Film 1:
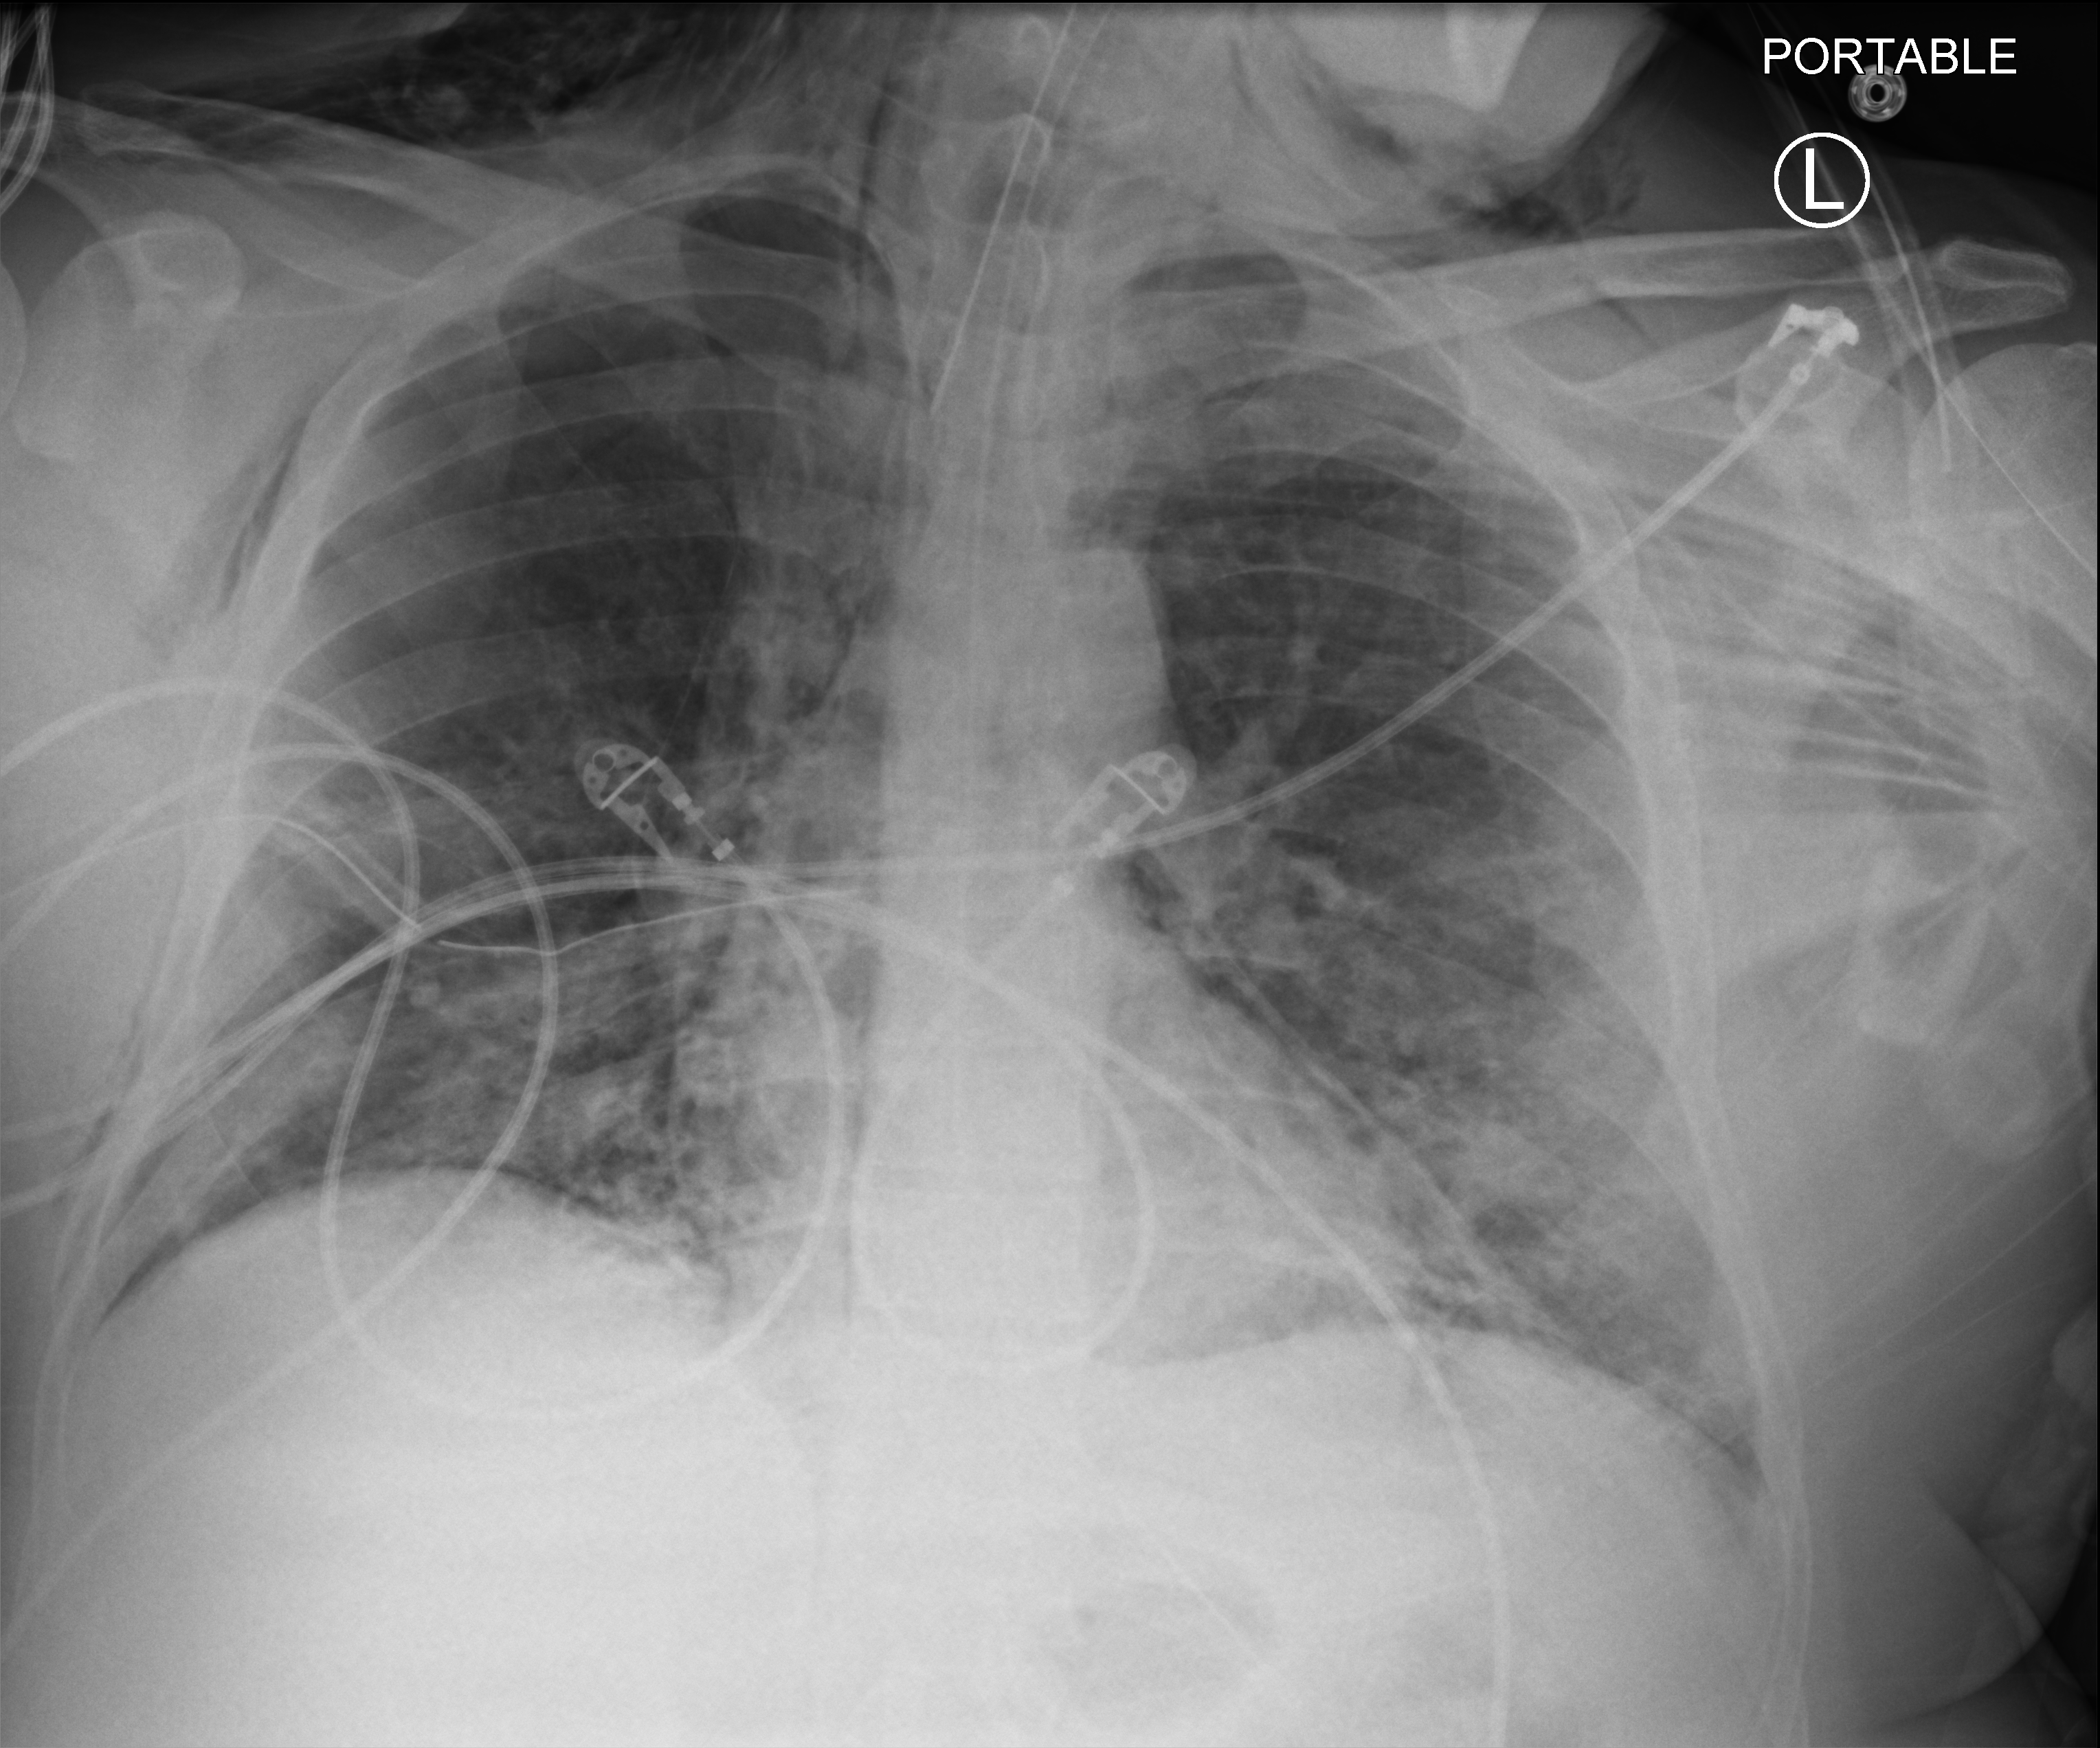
Chest X-ray, frontal view.
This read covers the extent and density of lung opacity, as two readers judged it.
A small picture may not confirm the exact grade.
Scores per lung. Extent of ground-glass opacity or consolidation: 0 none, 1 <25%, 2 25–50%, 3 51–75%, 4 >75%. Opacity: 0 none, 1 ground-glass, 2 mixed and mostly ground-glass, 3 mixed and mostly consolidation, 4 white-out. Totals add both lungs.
Reader 1: extent right 2, left 2 (total 4); opacity right 3, left 3 (total 6).
Reader 2: extent right 2, left 3 (total 5); opacity right 2, left 2 (total 4).
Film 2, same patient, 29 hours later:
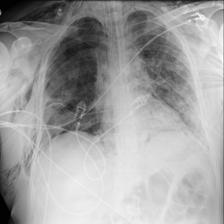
Reader 1: extent right 2, left 3 (total 5); opacity right 3, left 3 (total 6).
Reader 2: extent right 2, left 4 (total 6); opacity right 2, left 2 (total 4).
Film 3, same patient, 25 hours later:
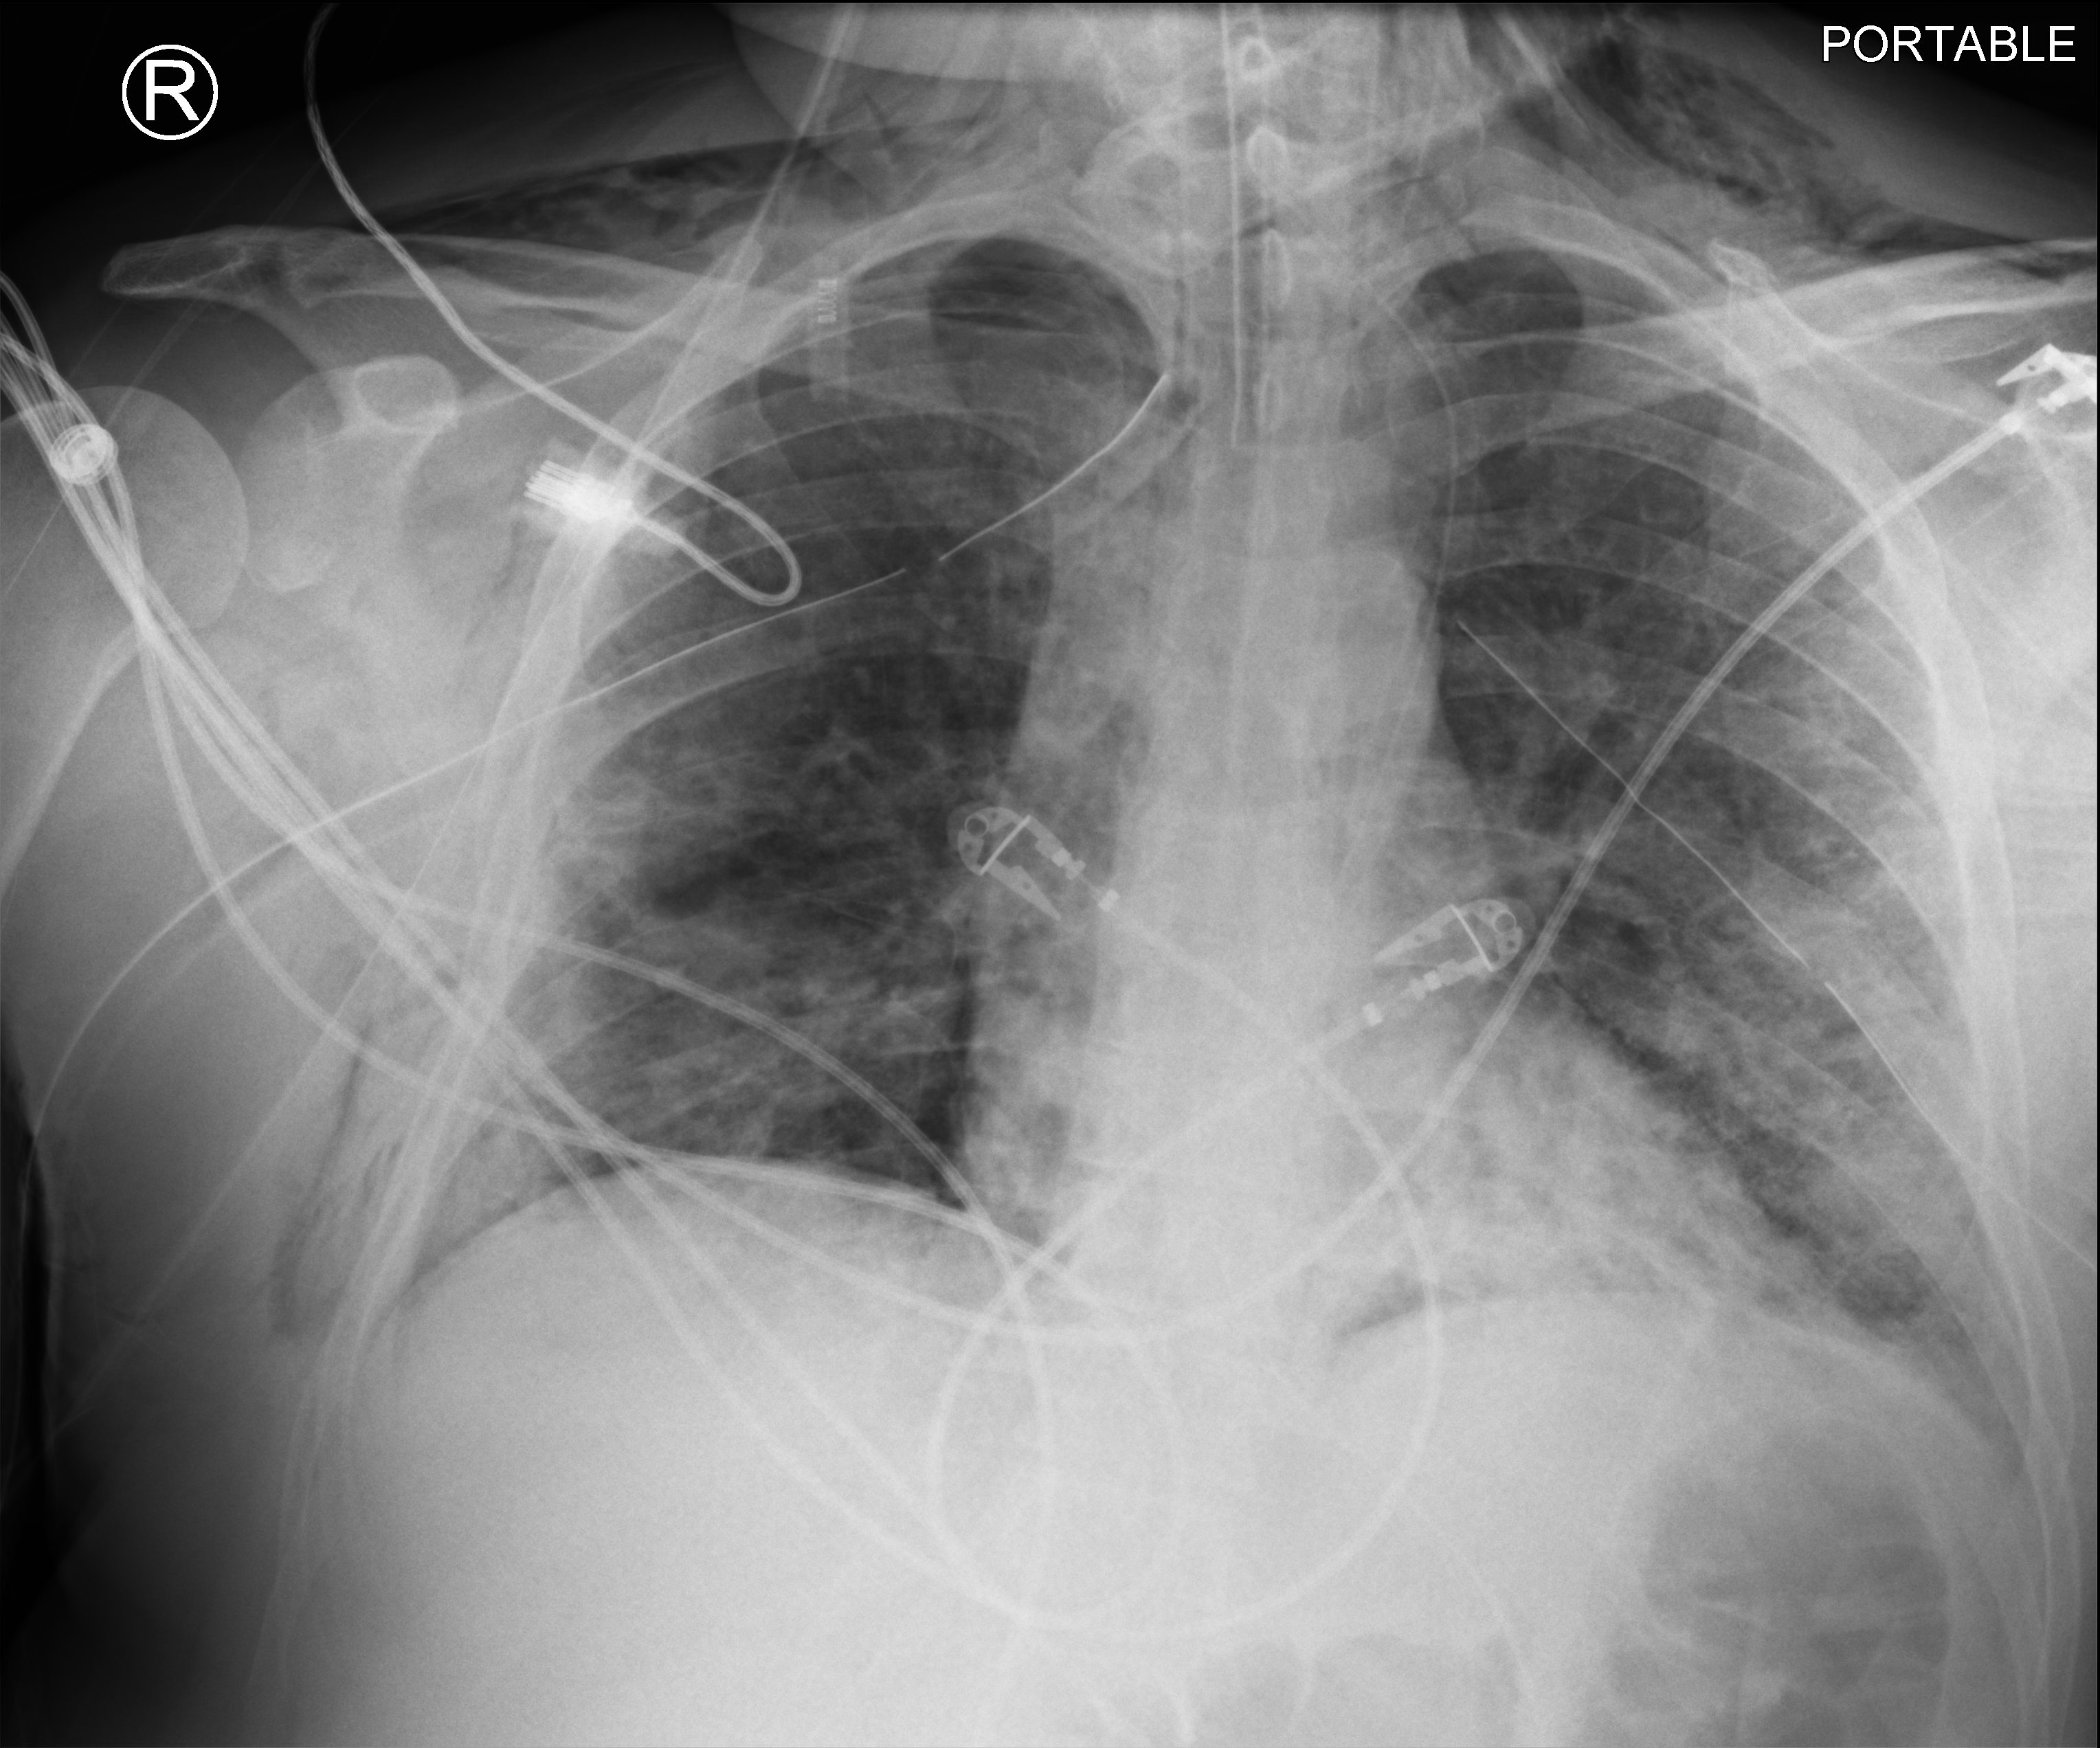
Reader 1: extent right 2, left 3 (total 5); opacity right 3, left 3 (total 6).
Reader 2: extent right 2, left 3 (total 5); opacity right 2, left 2 (total 4).
Mean total extent rose from 4.5 of 8 on the first film to 5 on the last.